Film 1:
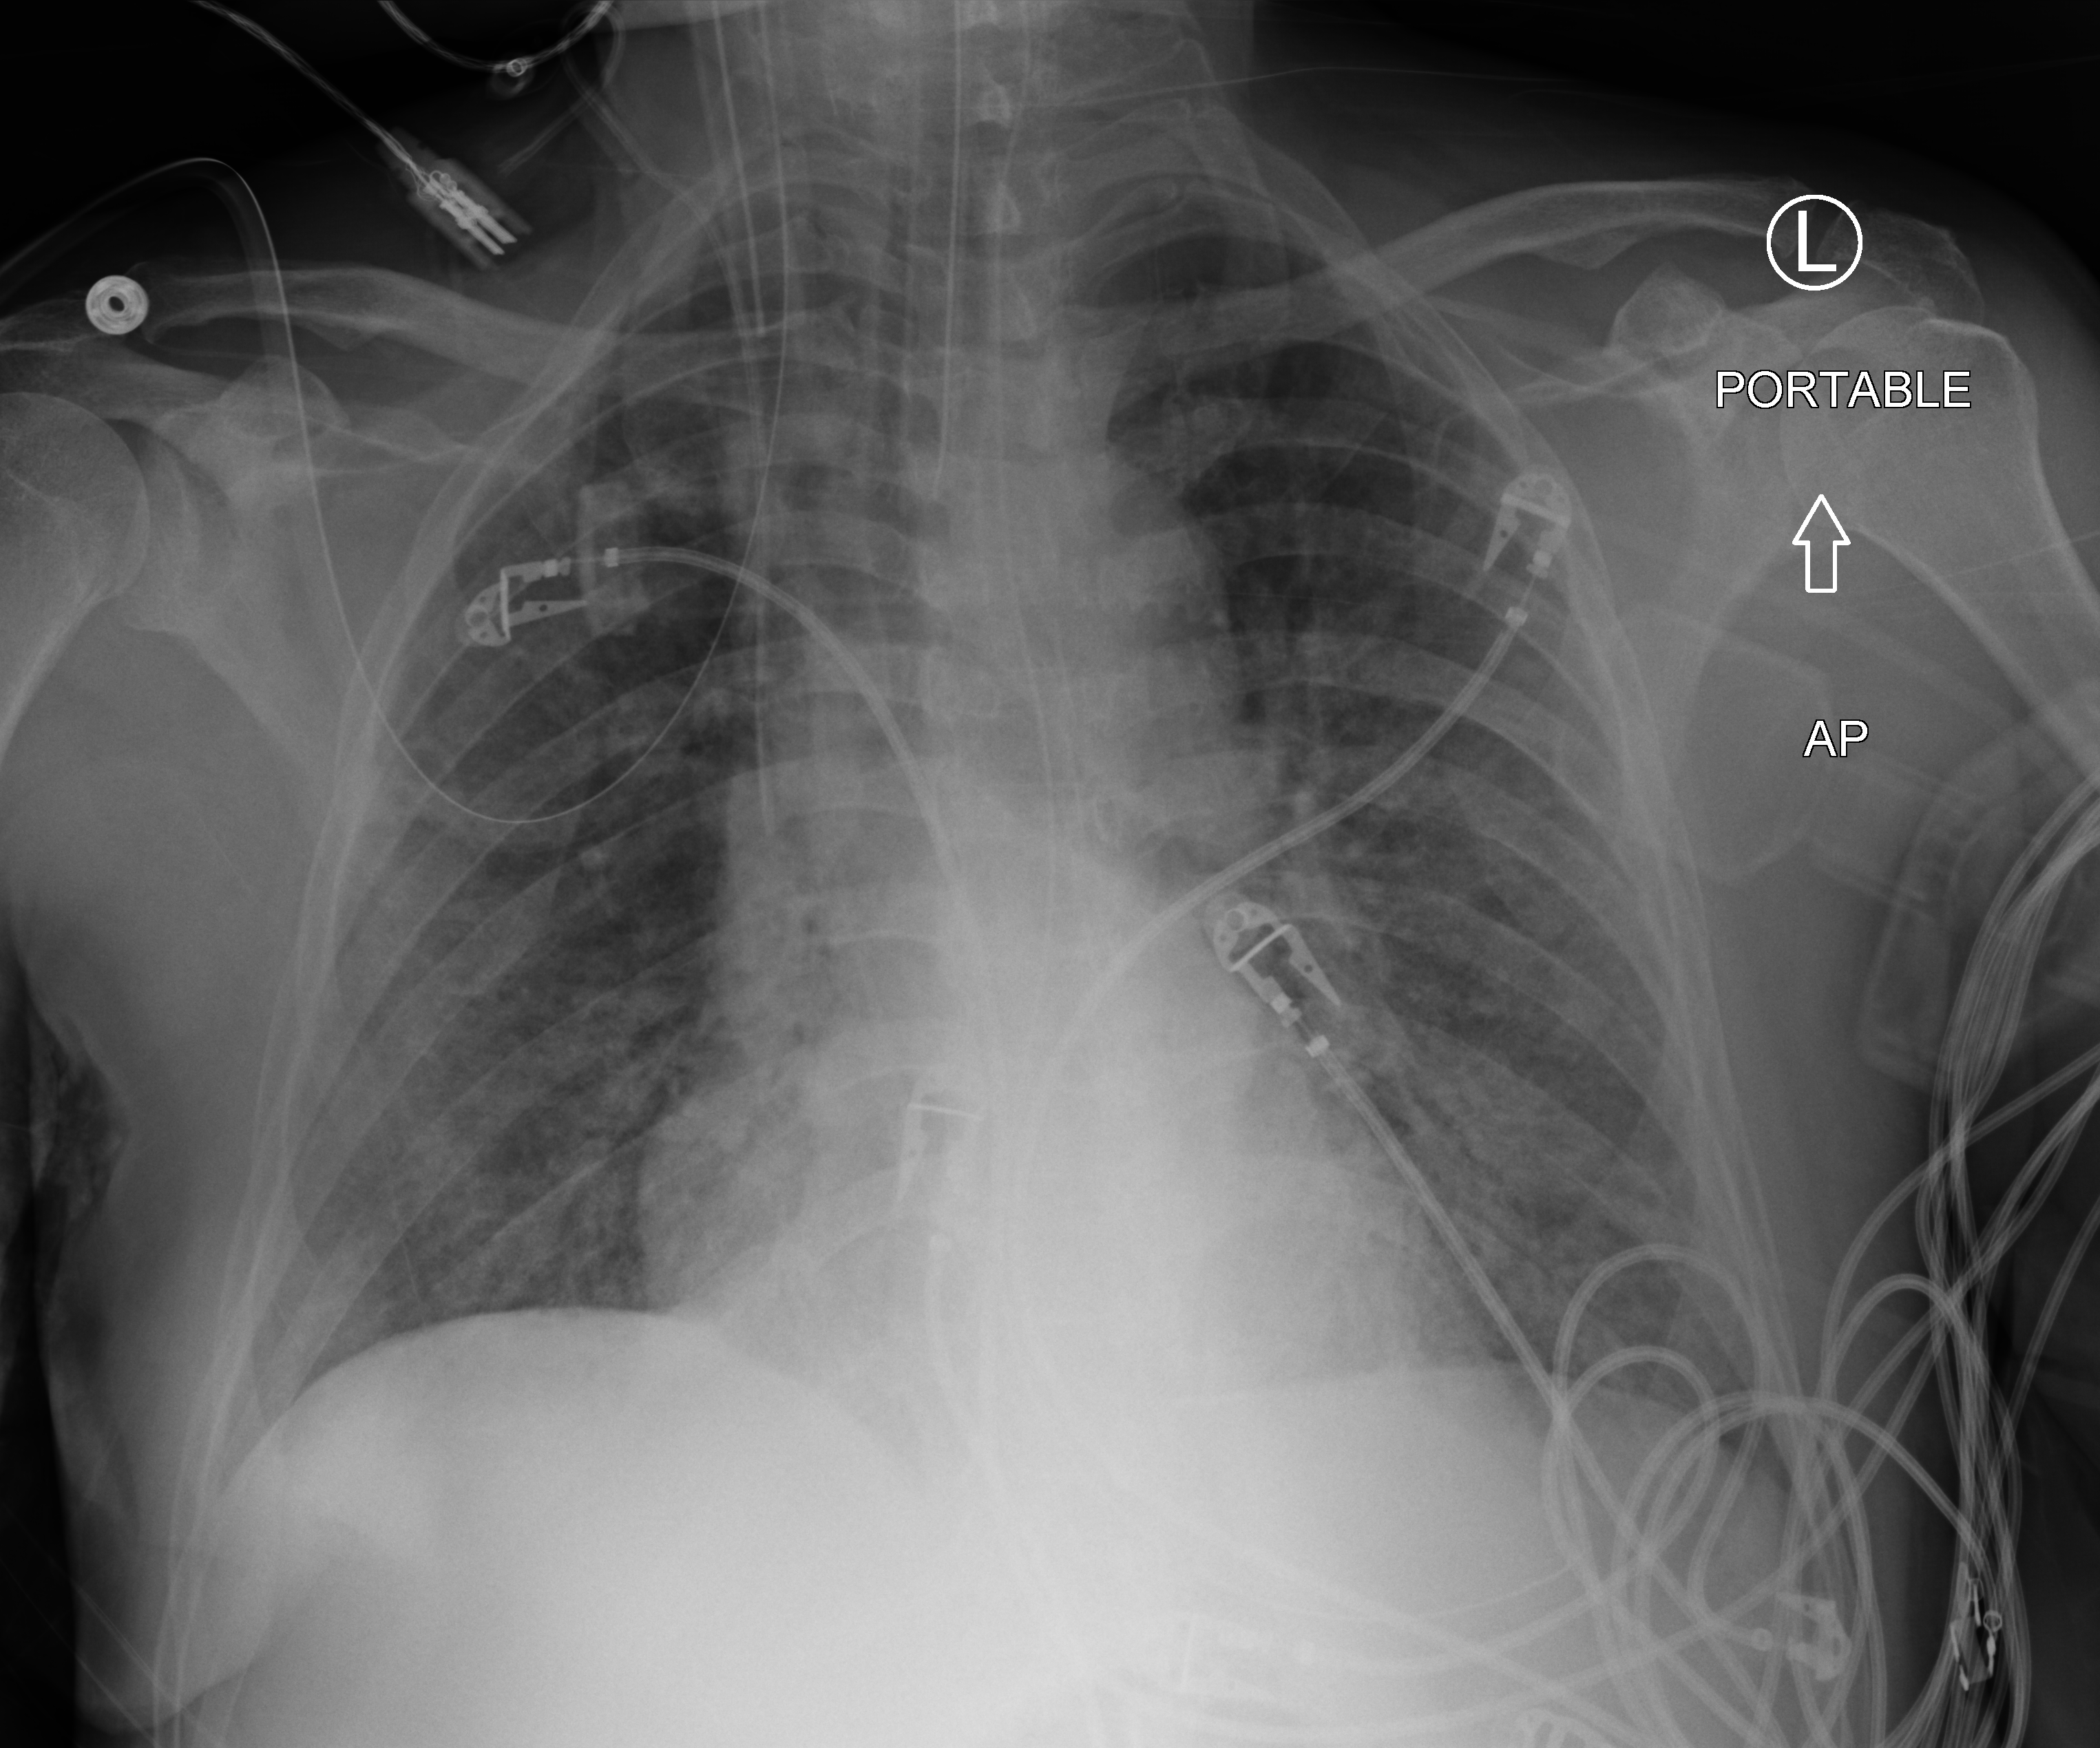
Frontal chest film.
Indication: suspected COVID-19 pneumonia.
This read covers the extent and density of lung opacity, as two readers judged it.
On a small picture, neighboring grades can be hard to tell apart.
Right lung: one reader saw mixed opacity, mostly ground-glass, involving 25–50%; the other saw ground-glass opacity, involving 51–75%. Left lung: one reader saw mixed opacity, mostly ground-glass, involving 25–50%; the other saw ground-glass opacity, involving 51–75%.
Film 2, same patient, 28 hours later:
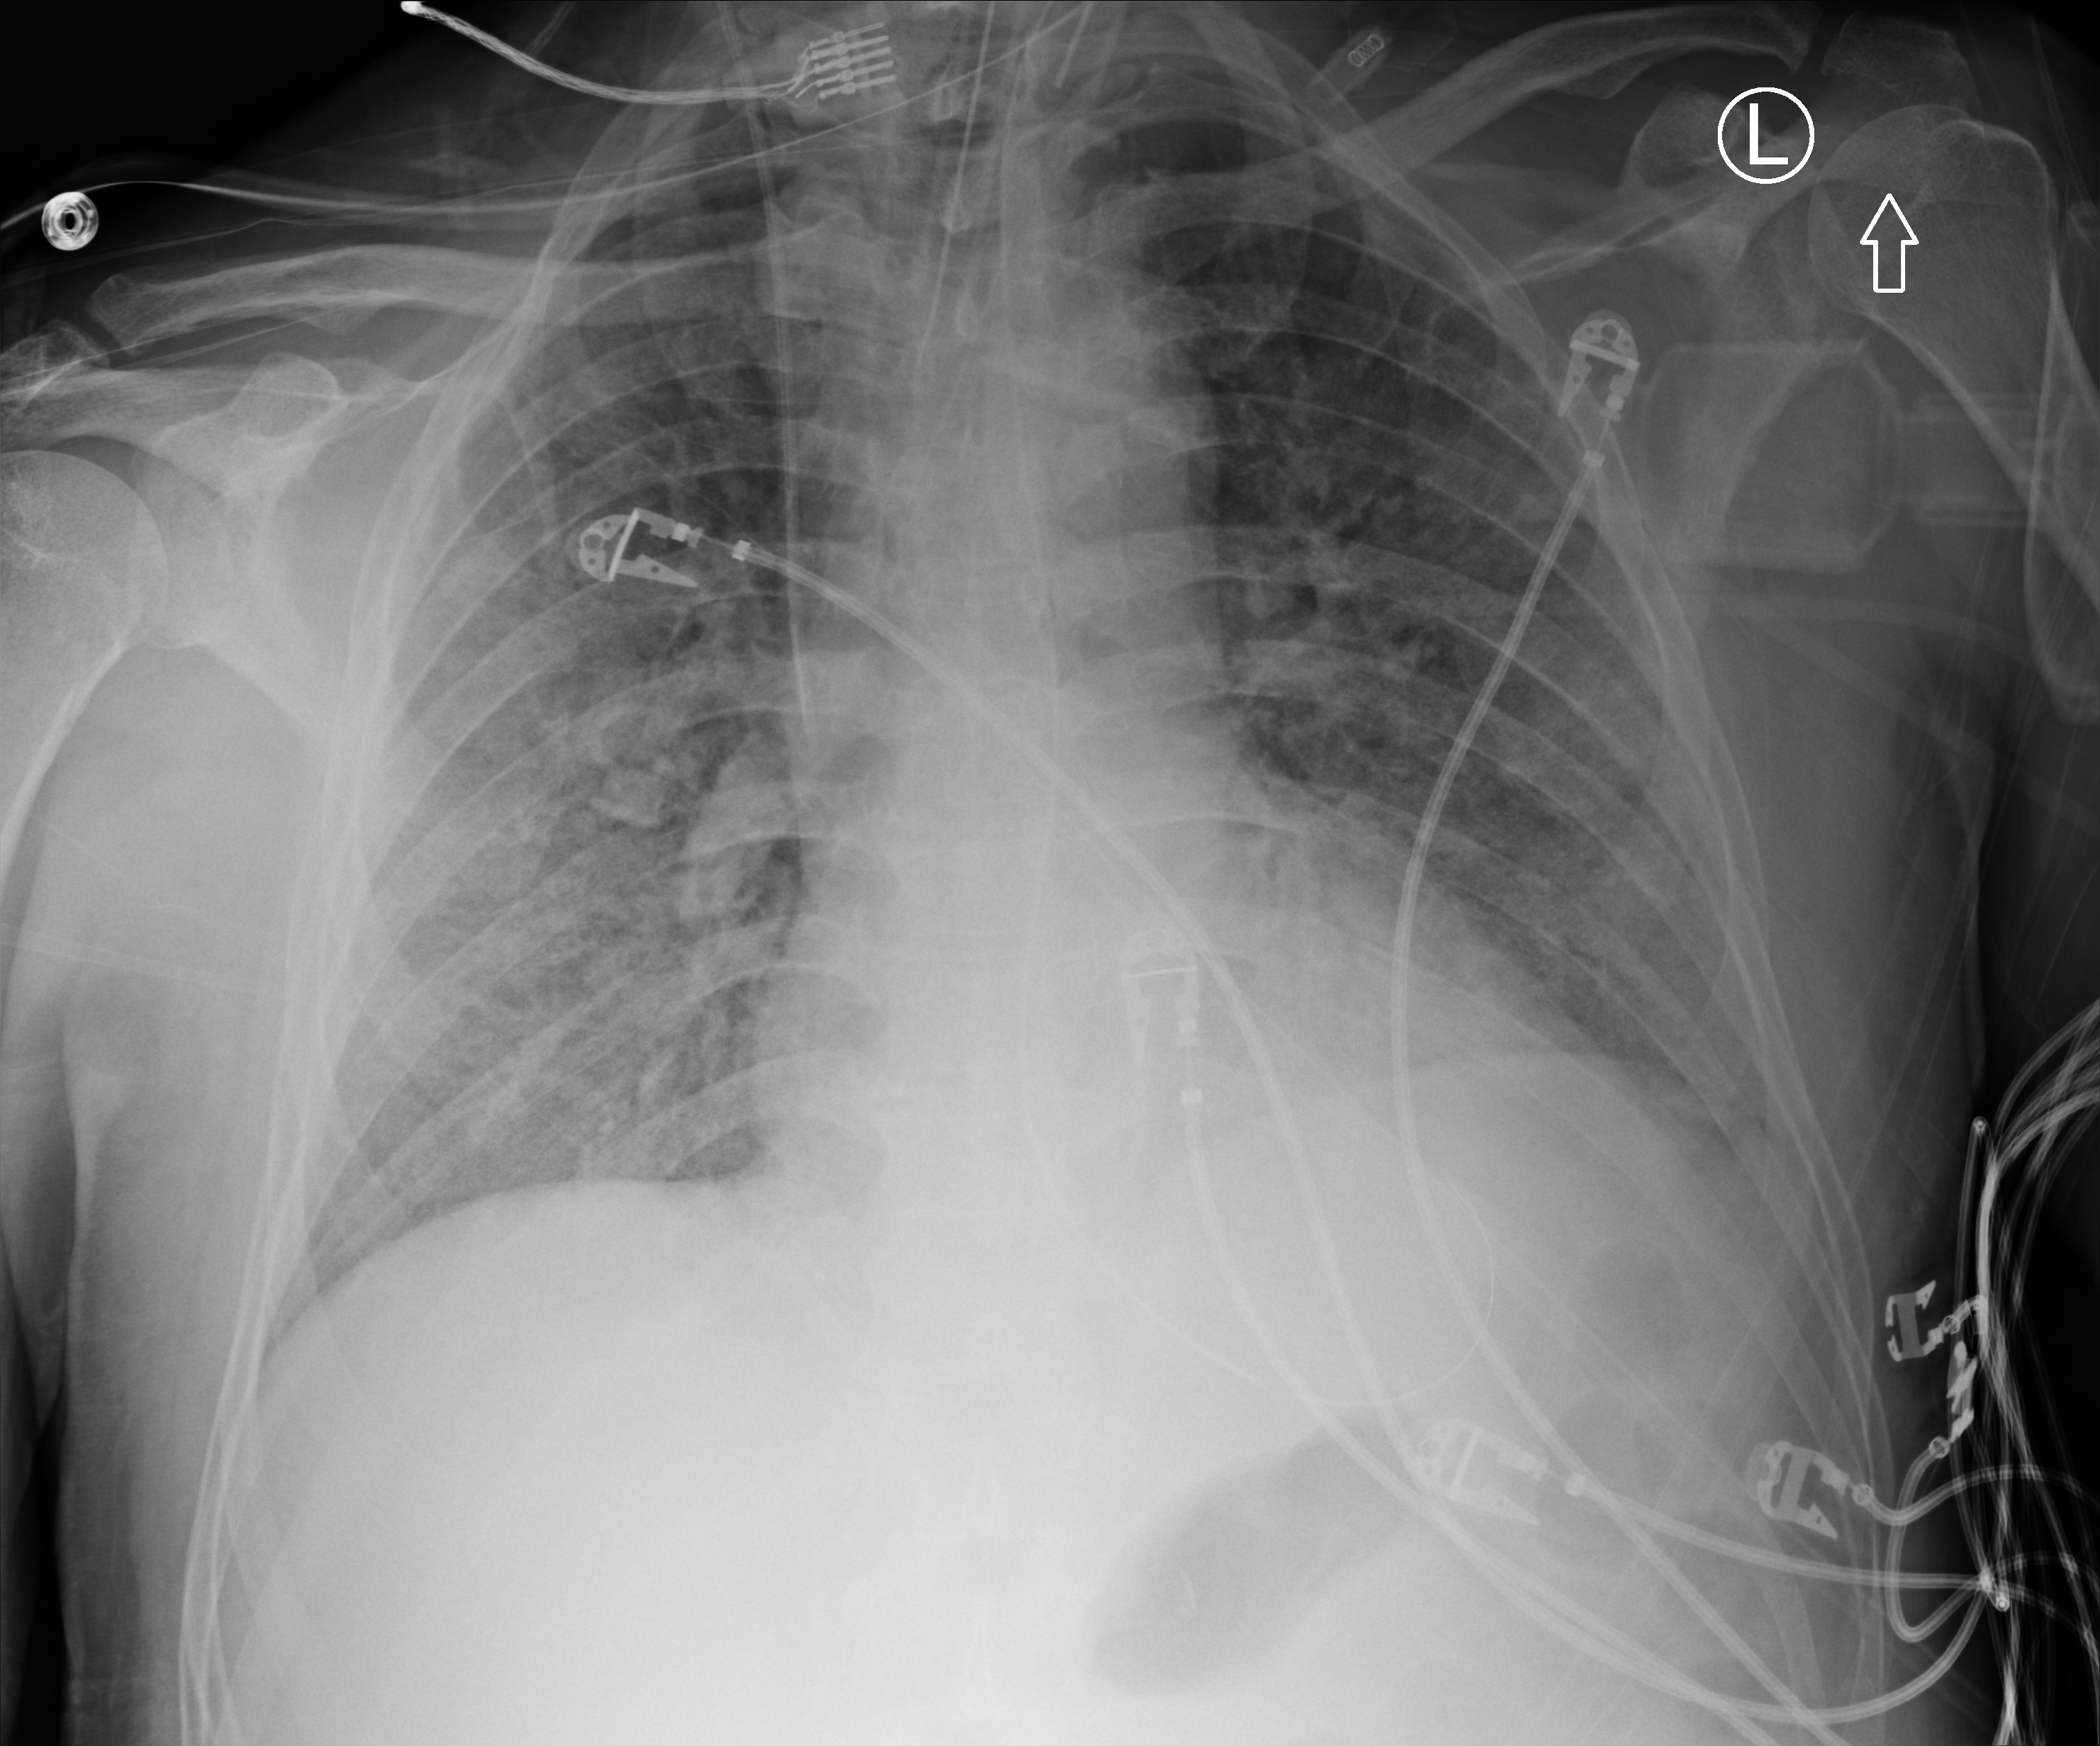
Right lung: mixed opacity, mostly ground-glass, involving 51–75%. Left lung: mixed opacity, mostly ground-glass, involving 25–75% (readers differ).
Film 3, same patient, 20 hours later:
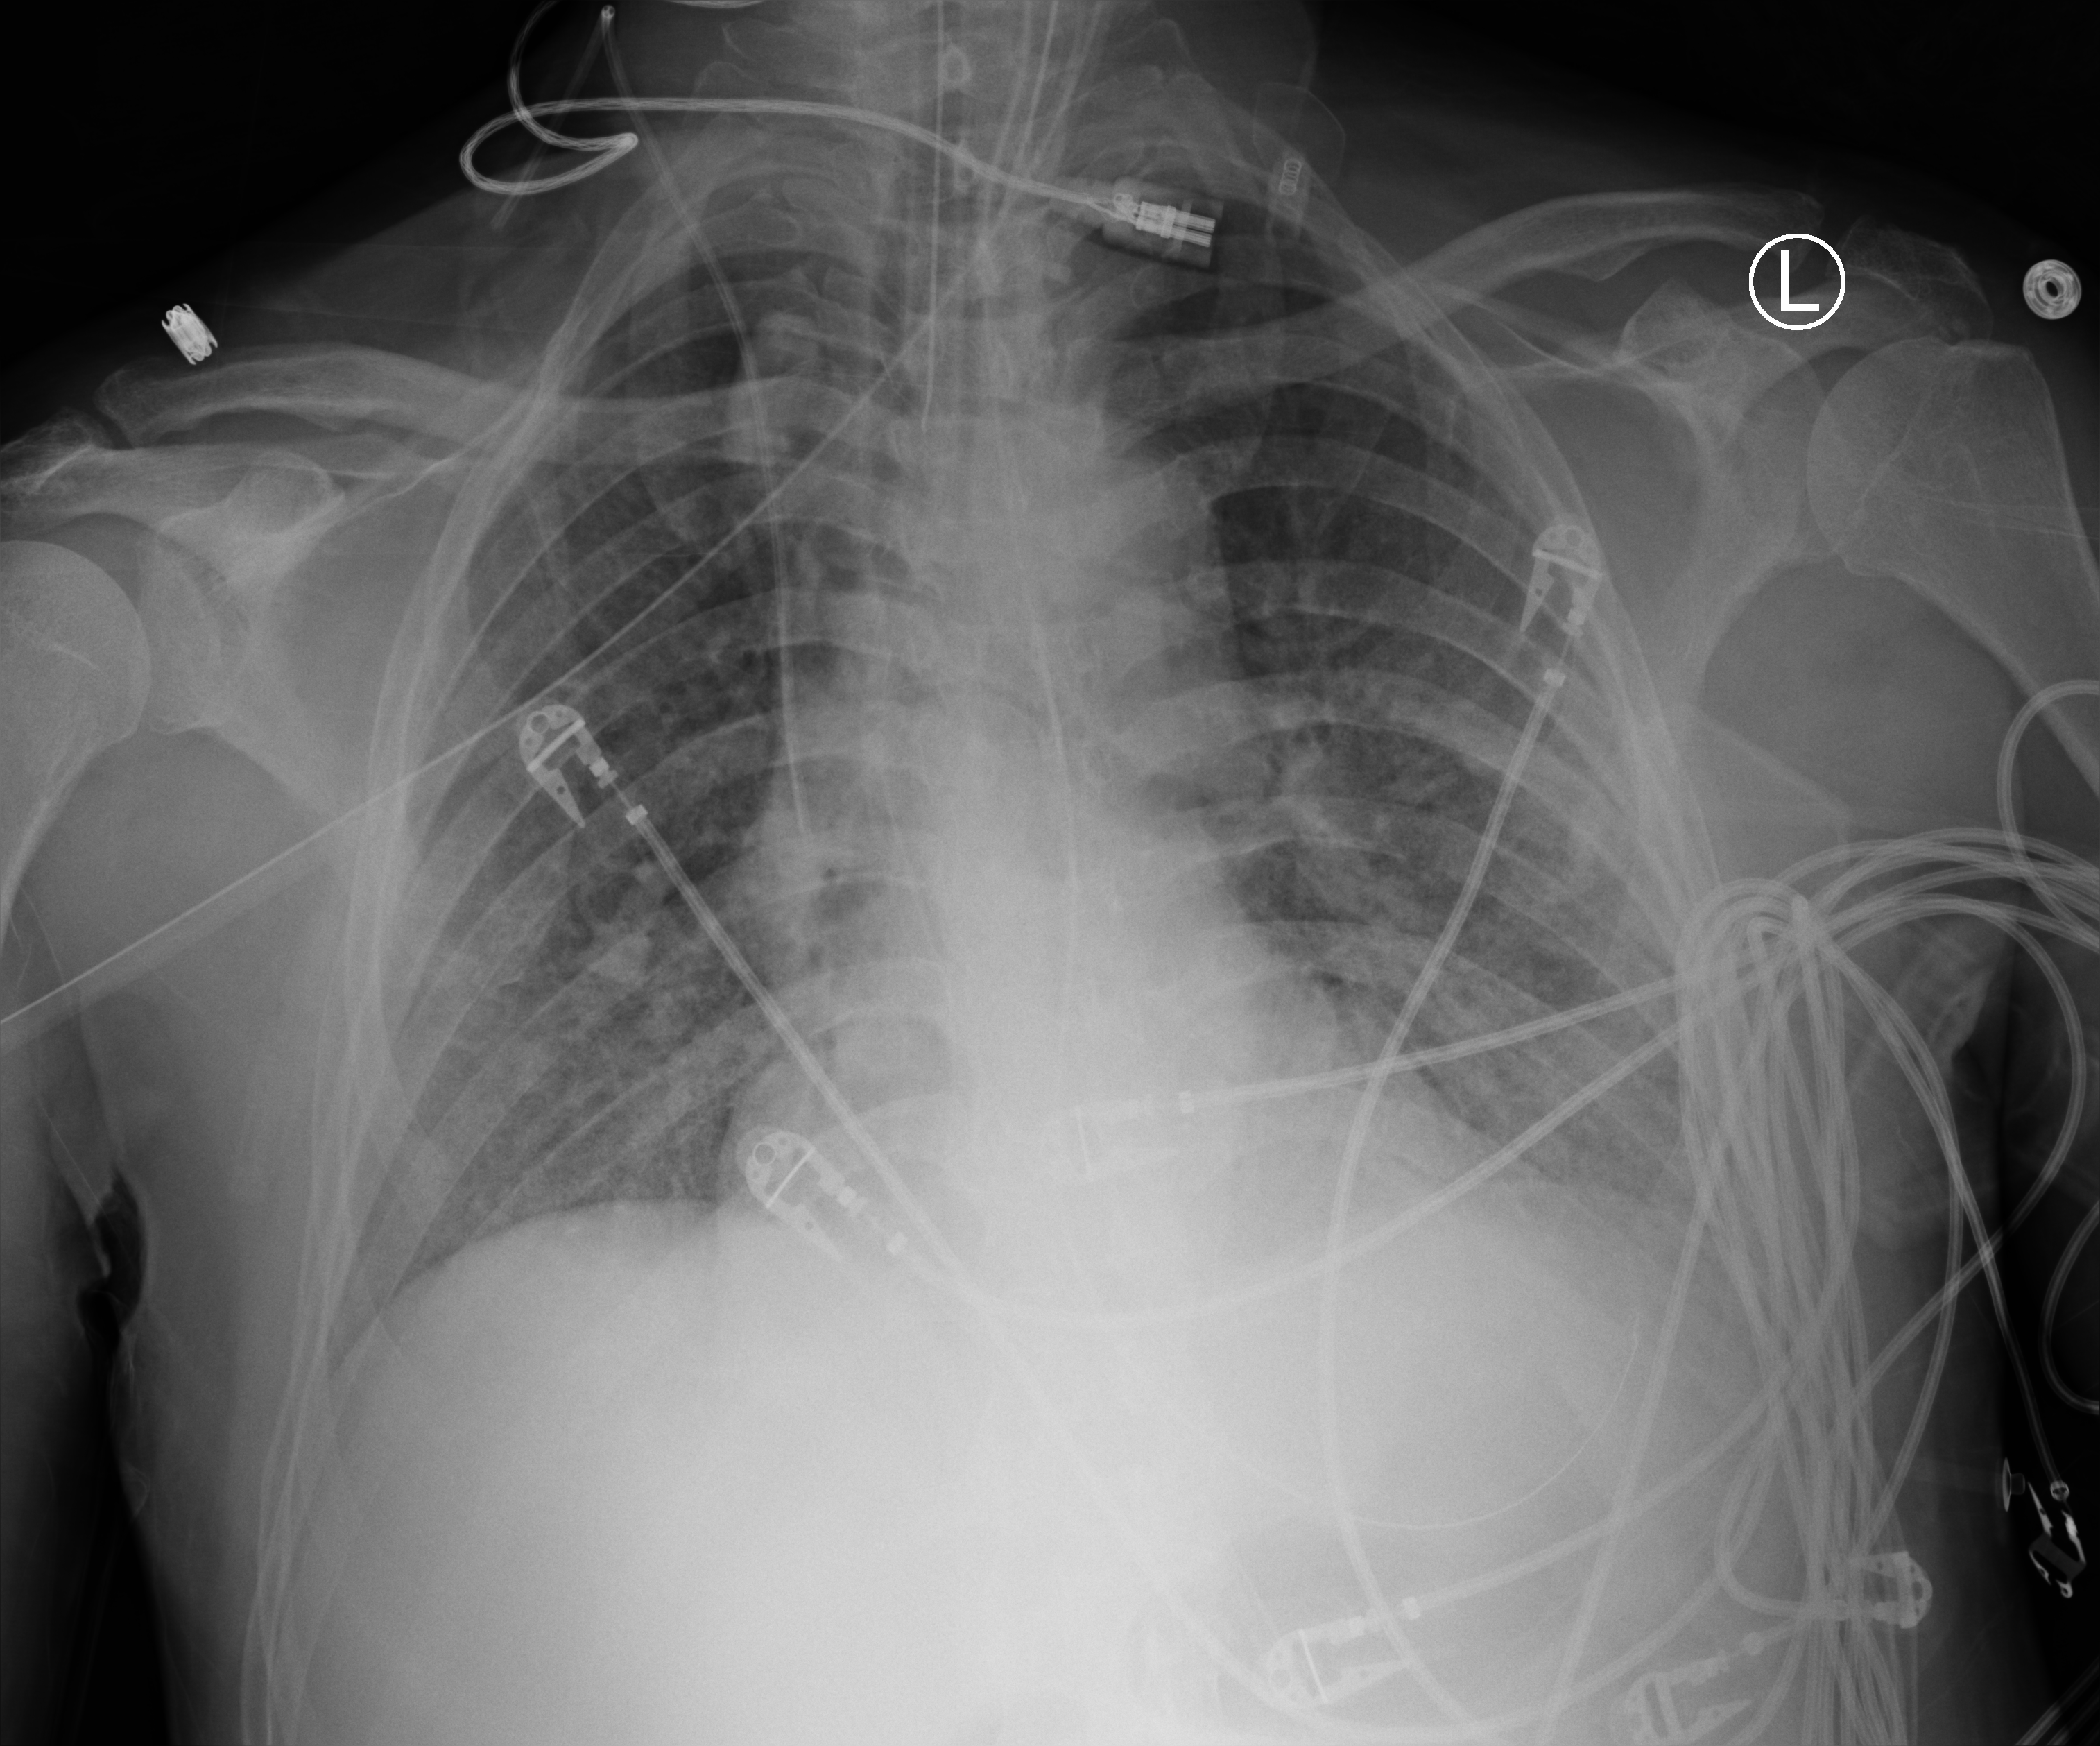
Right lung: mixed opacity, mostly ground-glass, involving 25–75% (readers differ). Left lung: mixed opacity, mostly ground-glass, involving 25–50%.
Mean total extent fell from 5 of 8 on the first film to 4.5 on the last.